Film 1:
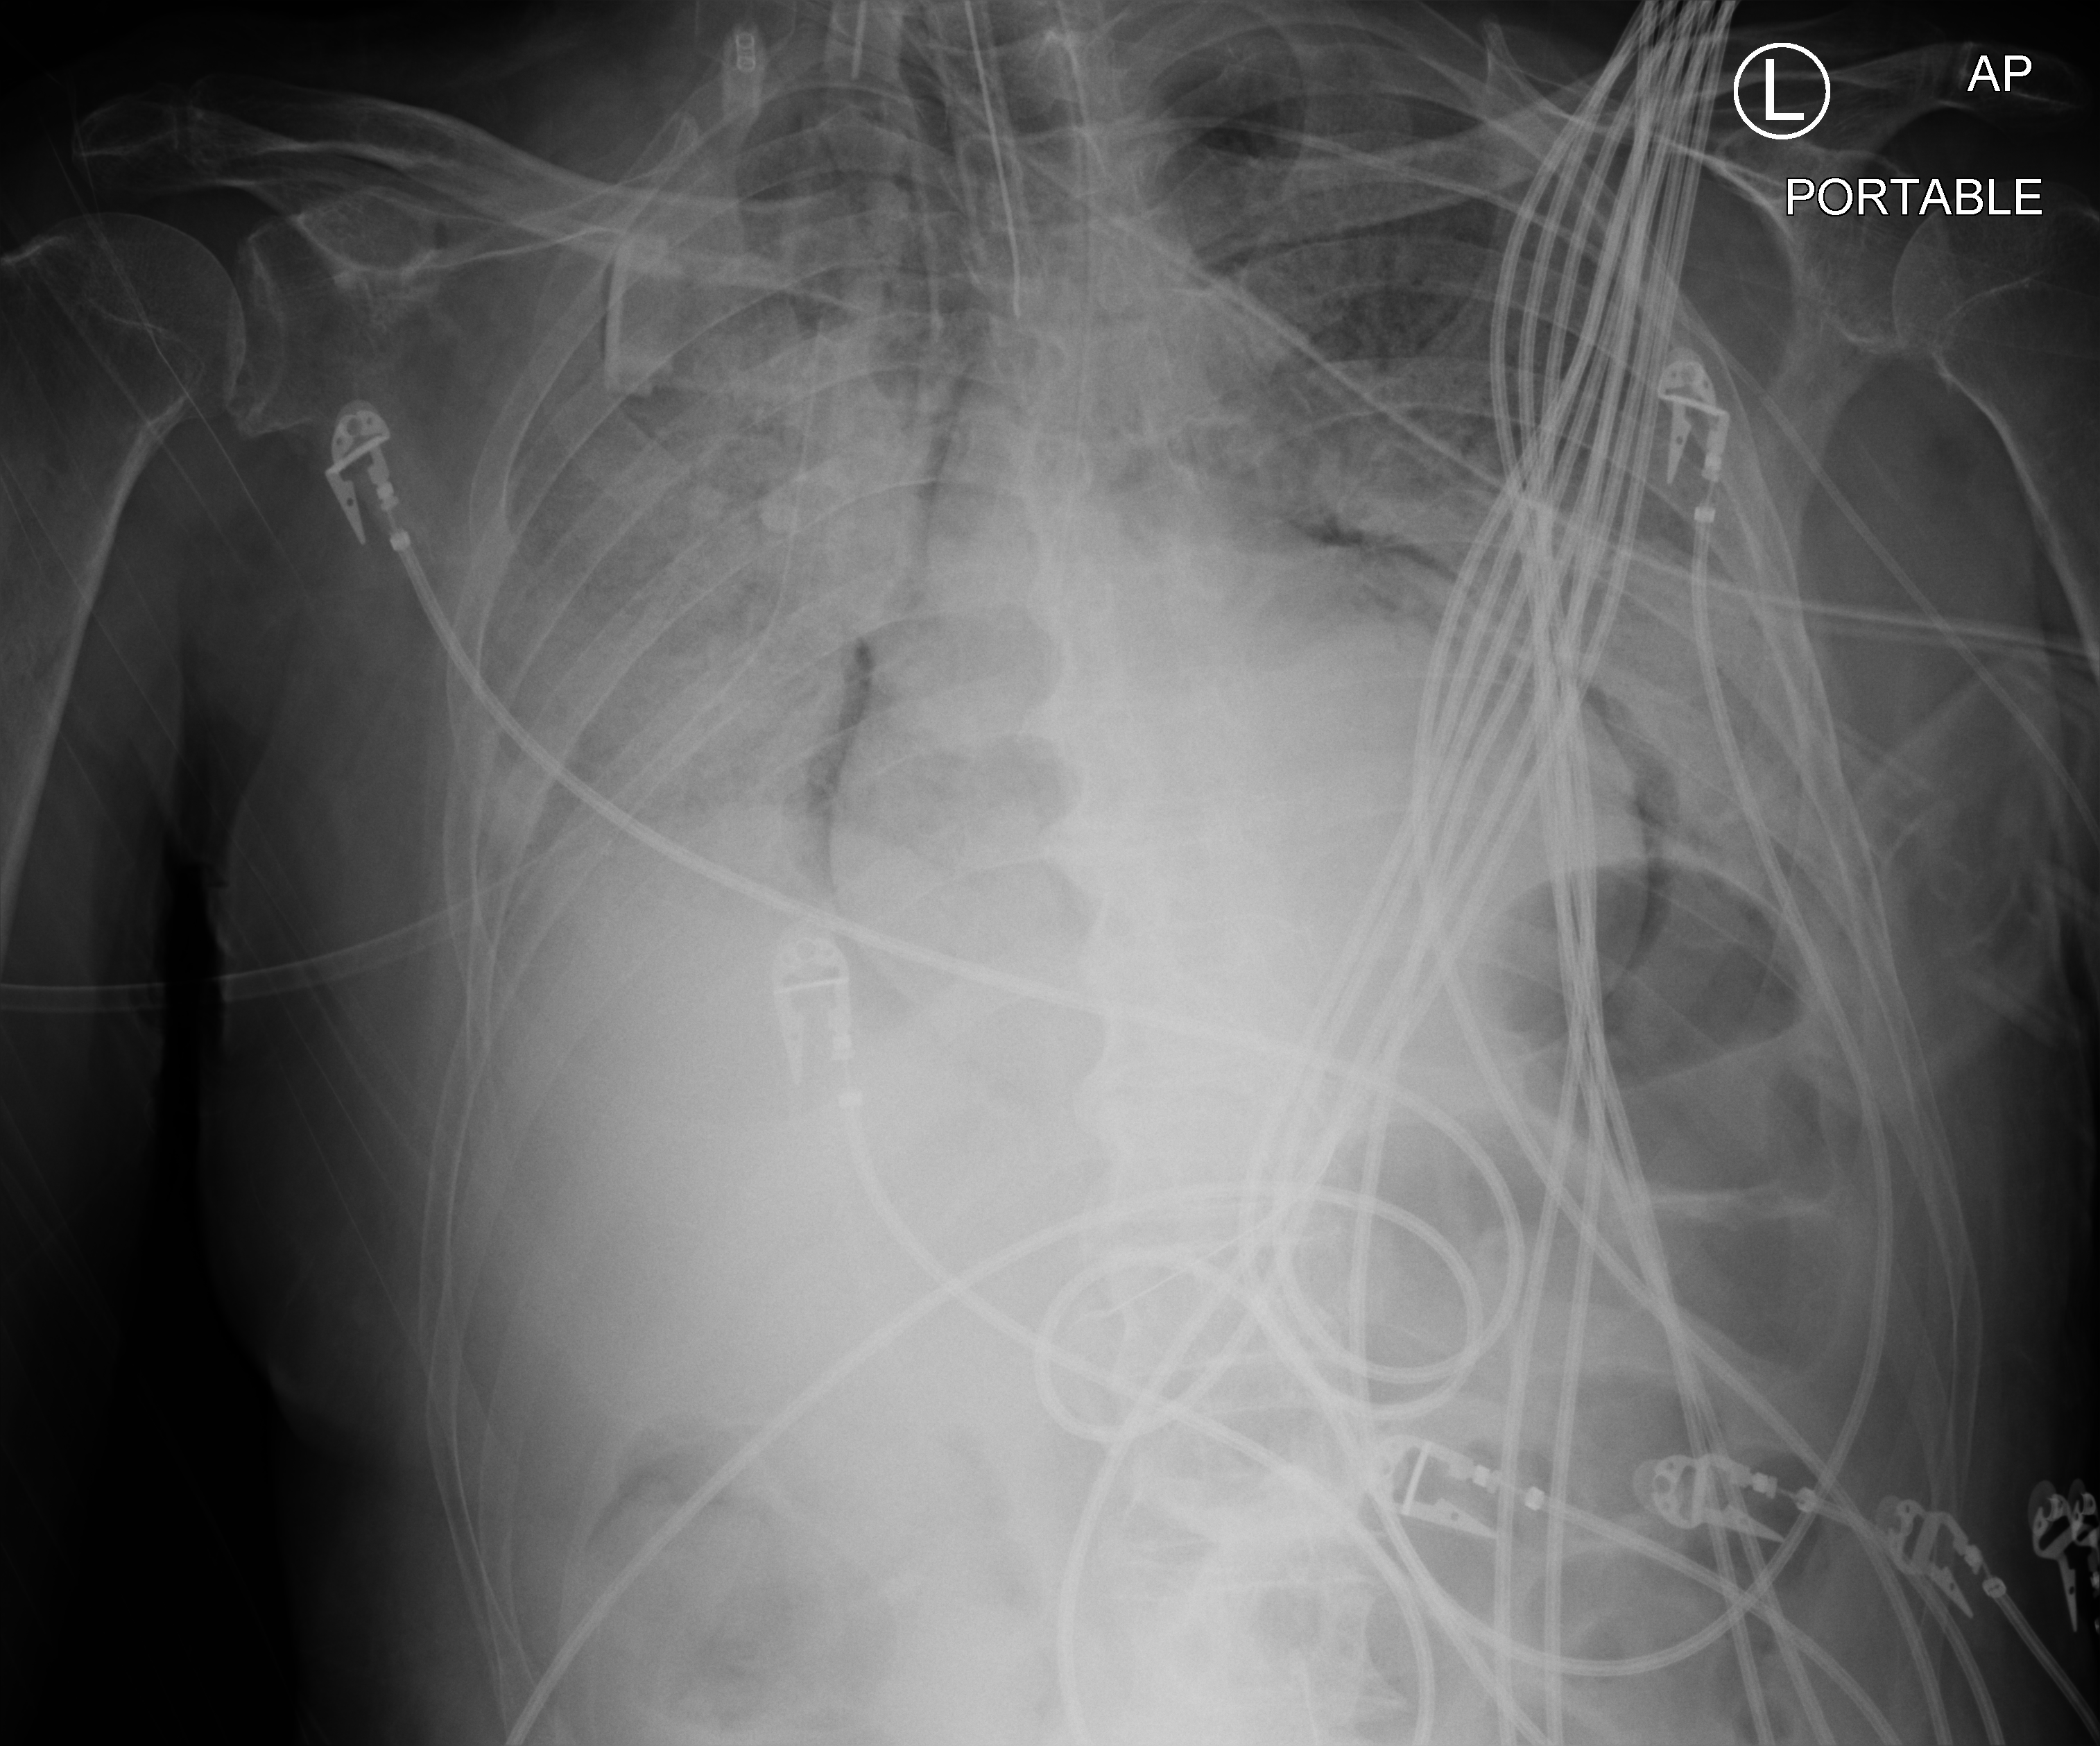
Chest X-ray, frontal view.
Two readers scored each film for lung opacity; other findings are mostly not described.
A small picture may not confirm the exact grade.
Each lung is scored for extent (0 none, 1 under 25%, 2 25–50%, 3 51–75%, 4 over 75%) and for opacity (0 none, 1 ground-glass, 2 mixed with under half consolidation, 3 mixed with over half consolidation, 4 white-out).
{"reads": [{"right_extent": 4, "right_opacity": 4, "left_extent": 4, "left_opacity": 4}, {"right_extent": 4, "right_opacity": 4, "left_extent": 4, "left_opacity": 3}]}
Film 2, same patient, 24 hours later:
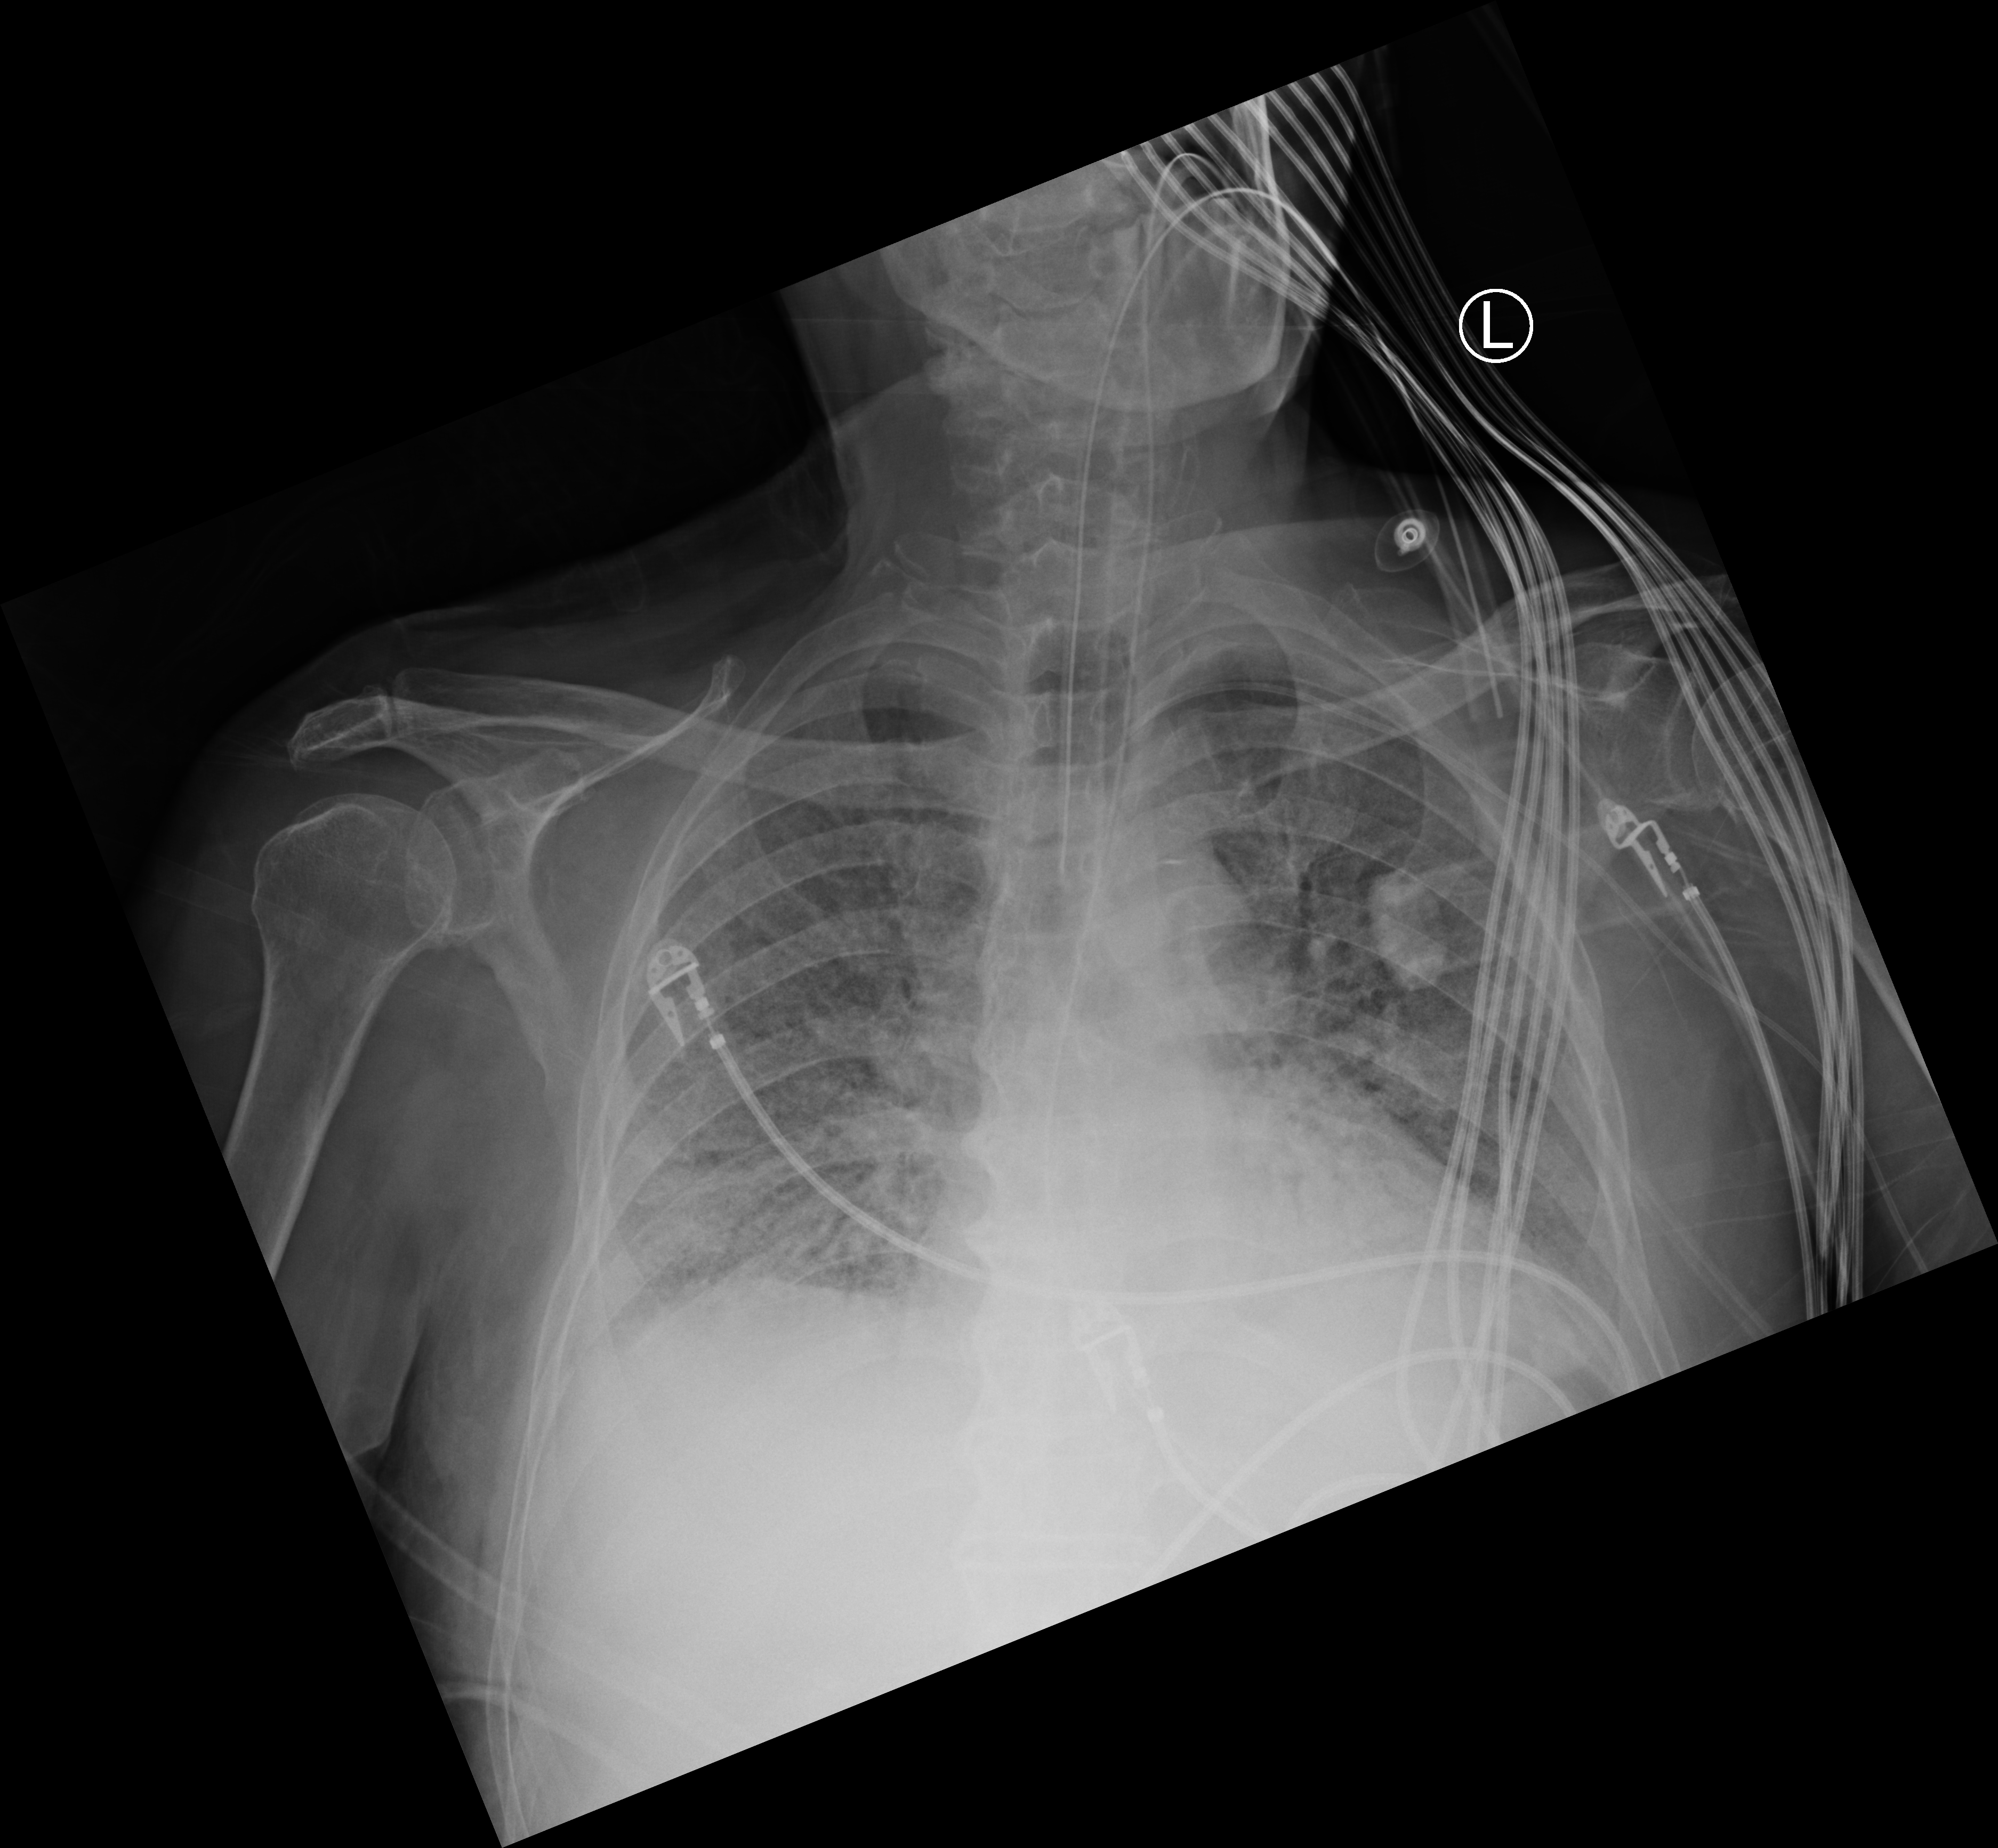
{"reads": [{"right_extent": 4, "right_opacity": 3, "left_extent": 4, "left_opacity": 3}, {"right_extent": 4, "right_opacity": 3, "left_extent": 4, "left_opacity": 3}]}
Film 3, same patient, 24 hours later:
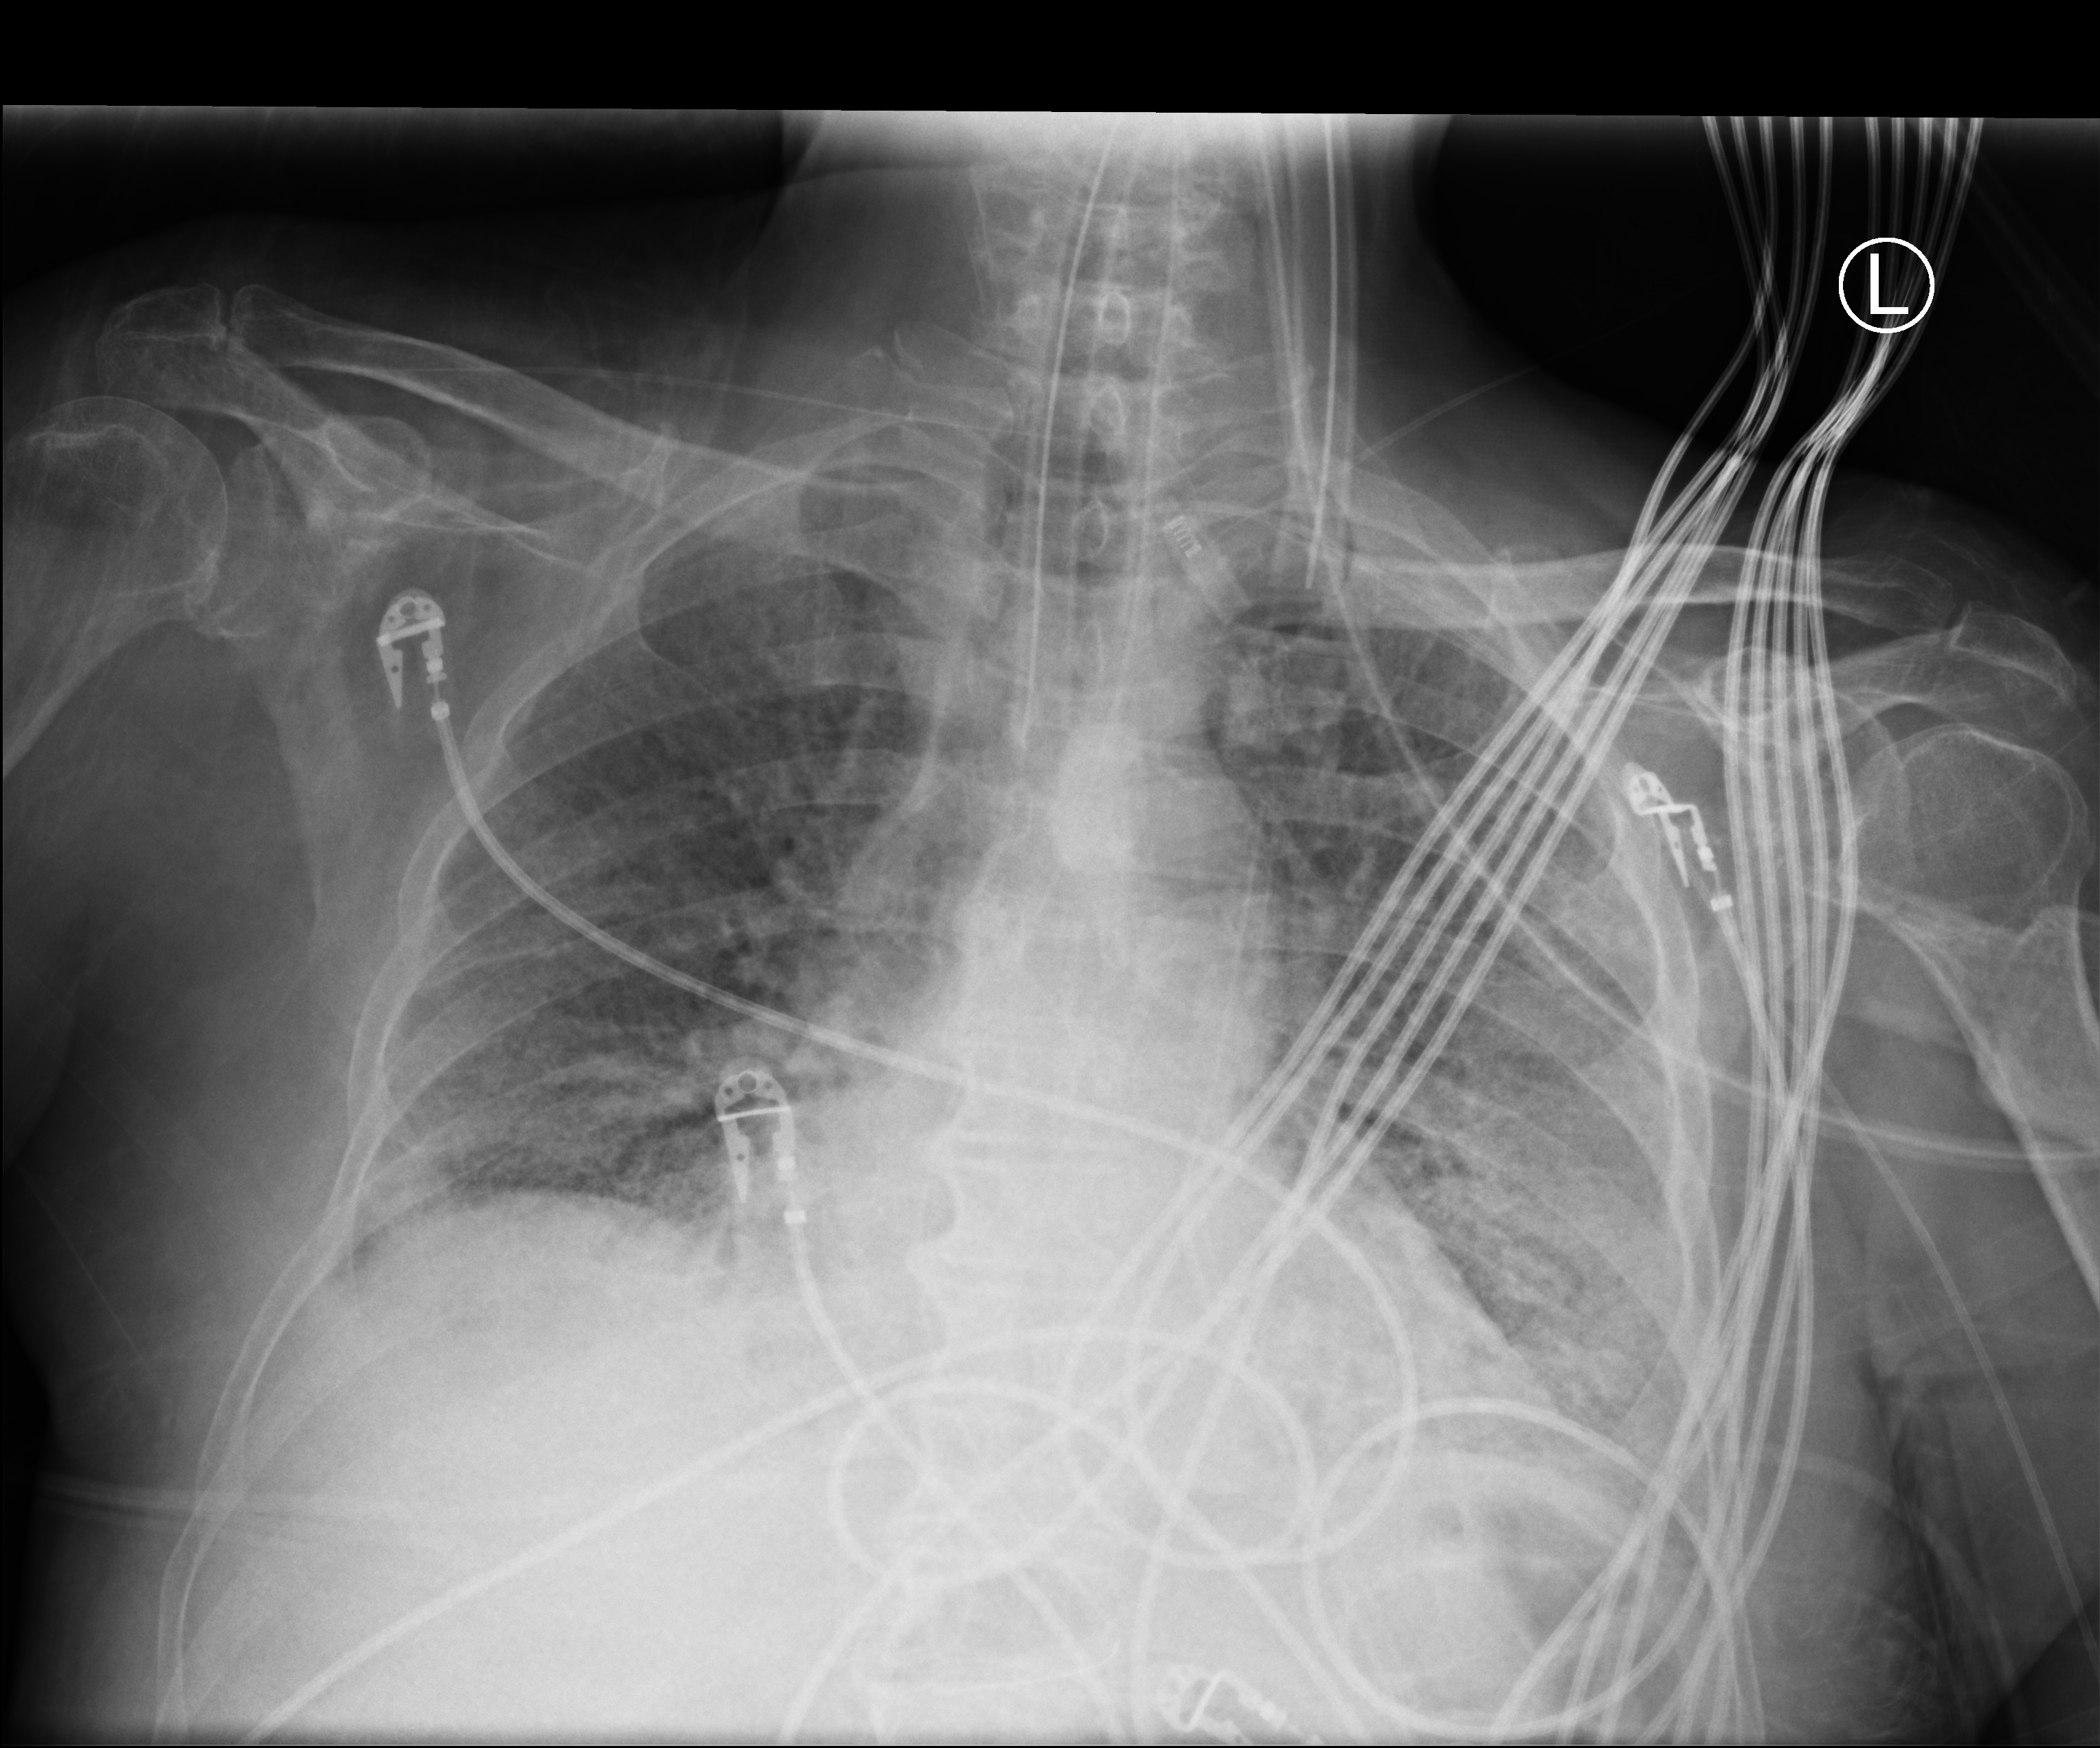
{"reads": [{"right_extent": 2, "right_opacity": 2, "left_extent": 4, "left_opacity": 3}, {"right_extent": 4, "right_opacity": 2, "left_extent": 4, "left_opacity": 3}]}
Mean total extent fell from 8 of 8 on the first film to 7 on the last.